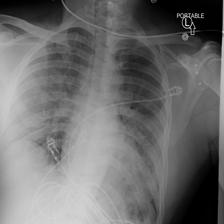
Frontal chest film.
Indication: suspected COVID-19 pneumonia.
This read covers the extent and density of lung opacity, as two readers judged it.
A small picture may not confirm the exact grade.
Right lung: mixed opacity, mostly consolidation, involving 51–75%. Left lung: mixed opacity, mostly consolidation, involving 51–75%.